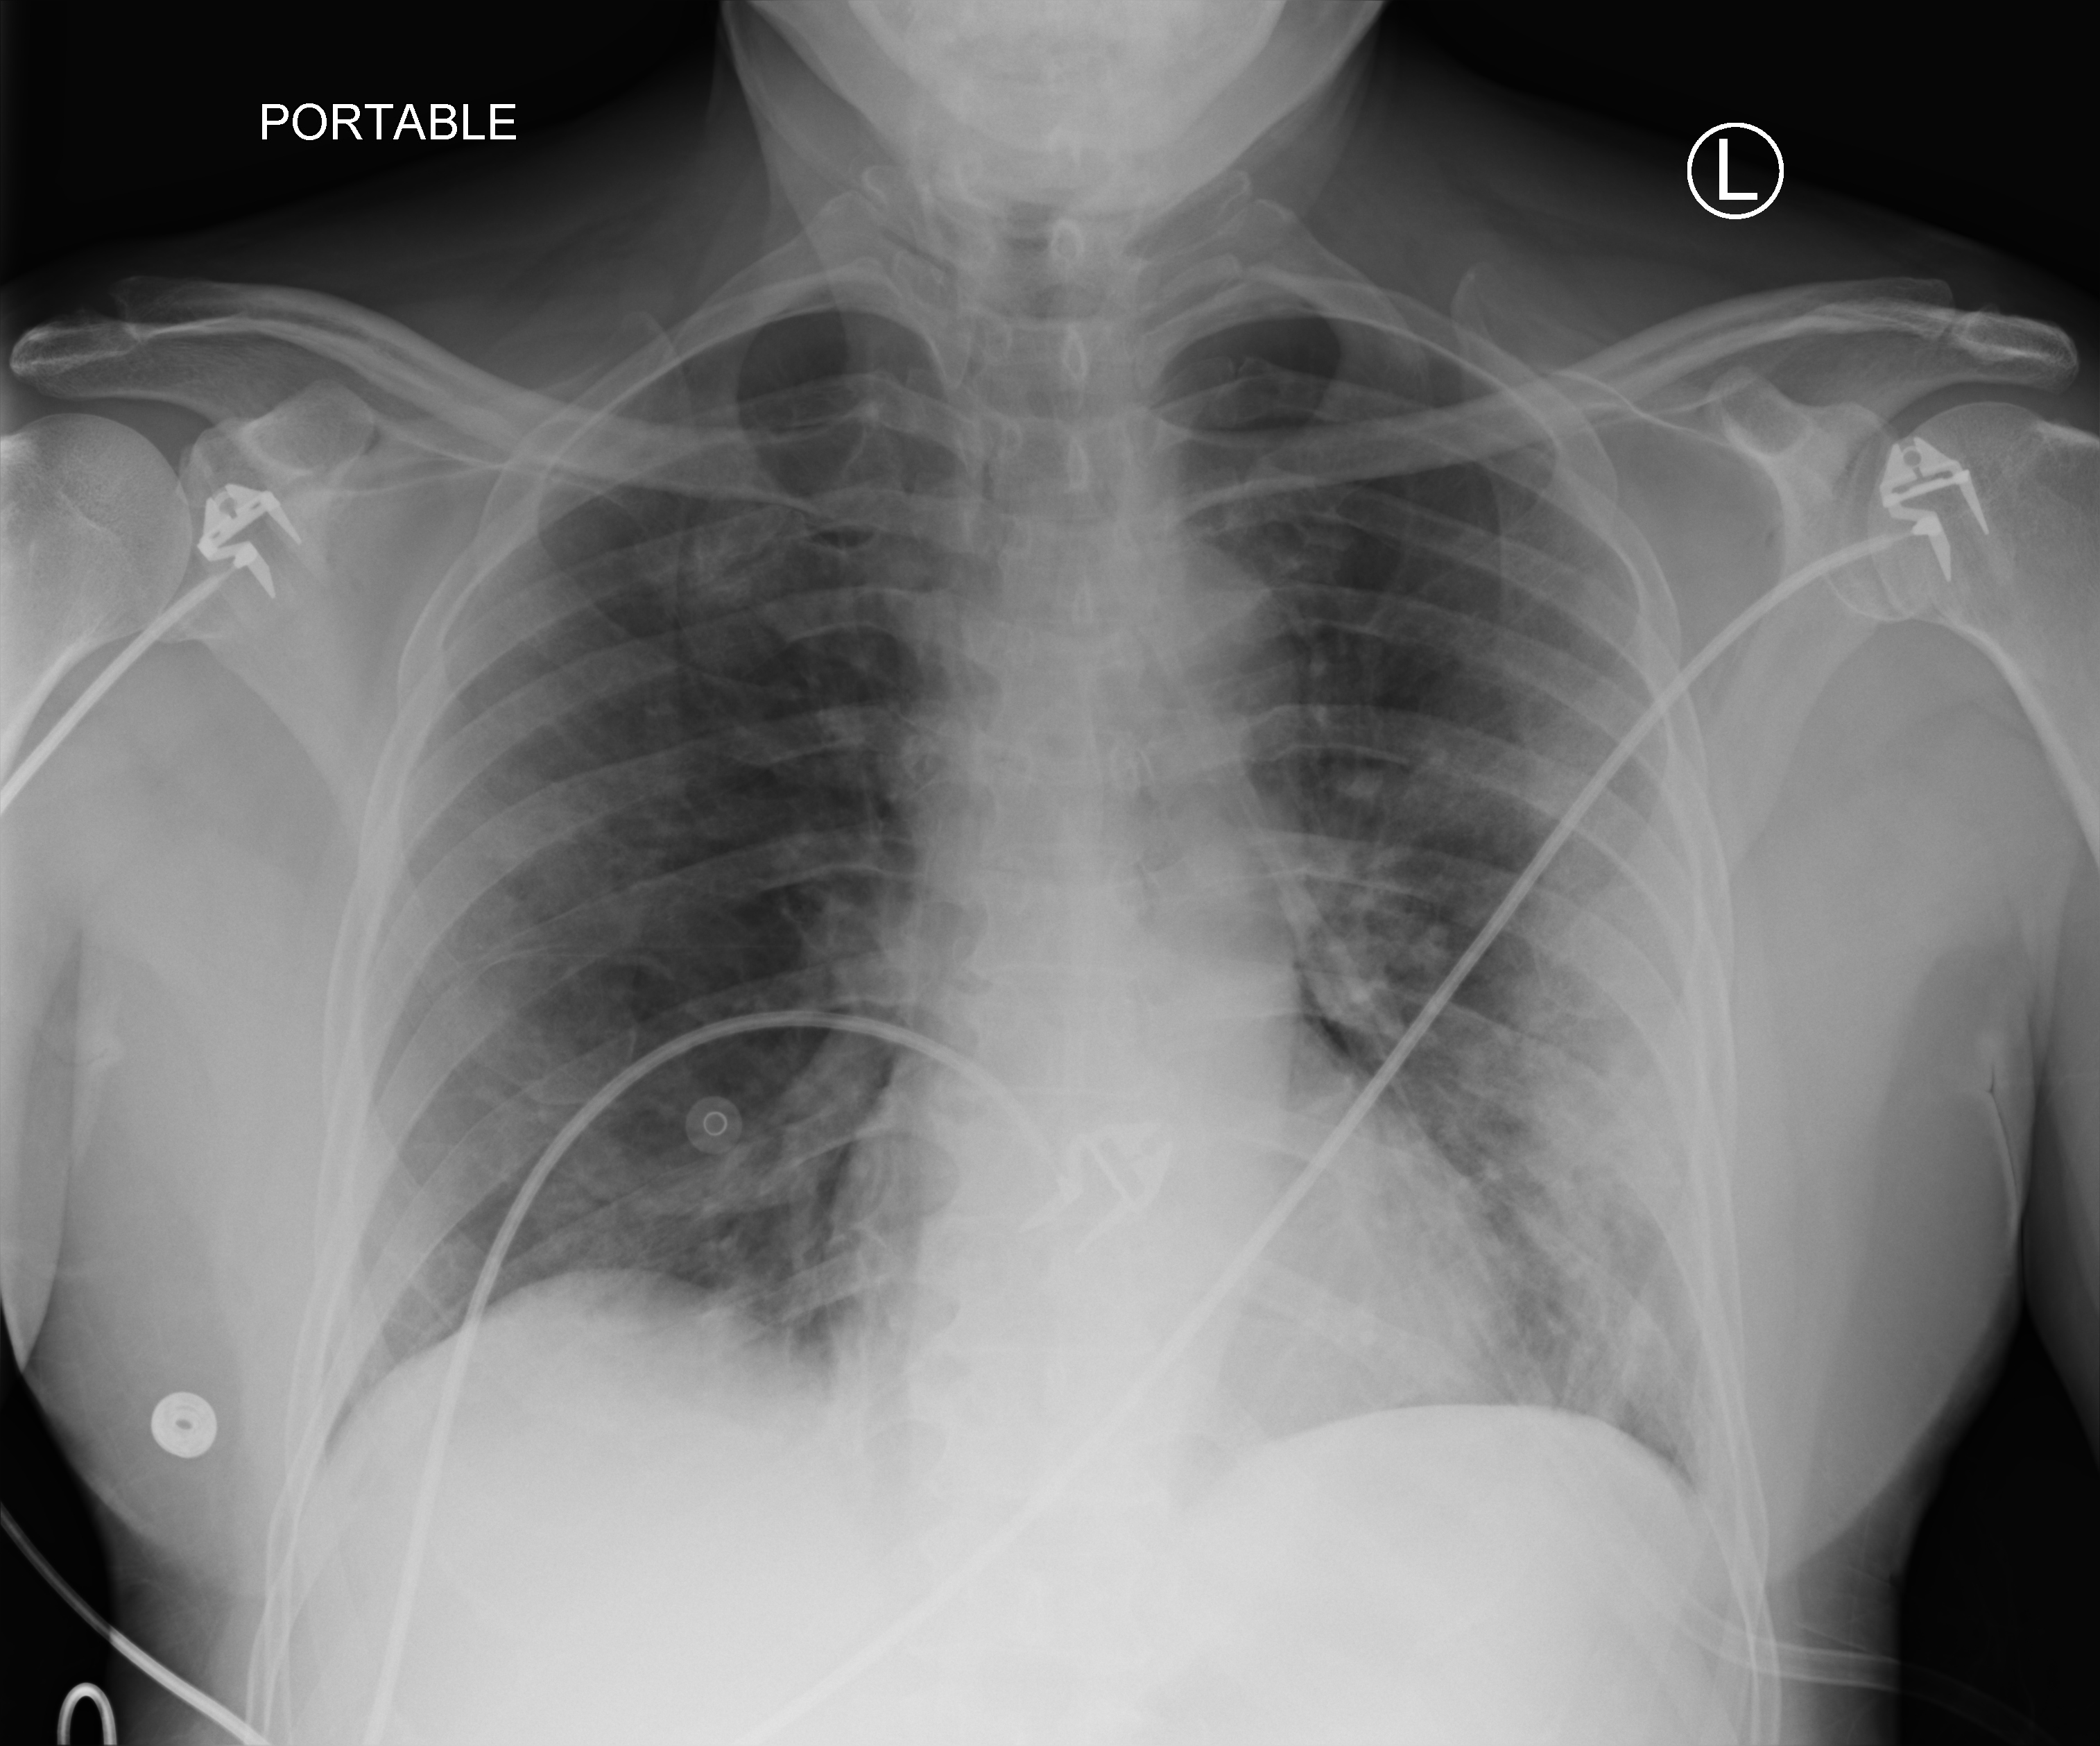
Frontal chest film.
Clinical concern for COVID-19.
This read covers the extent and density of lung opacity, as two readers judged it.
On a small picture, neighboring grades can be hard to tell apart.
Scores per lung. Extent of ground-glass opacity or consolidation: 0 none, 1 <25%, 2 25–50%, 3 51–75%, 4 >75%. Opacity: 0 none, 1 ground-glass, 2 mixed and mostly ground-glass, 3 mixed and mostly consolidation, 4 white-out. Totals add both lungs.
{"reads": [{"right_extent": 1, "right_opacity": 1, "left_extent": 2, "left_opacity": 2}, {"right_extent": 0, "right_opacity": 0, "left_extent": 3, "left_opacity": 2}]}